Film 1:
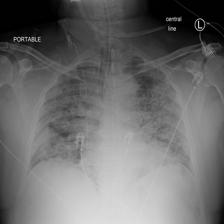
Frontal chest film.
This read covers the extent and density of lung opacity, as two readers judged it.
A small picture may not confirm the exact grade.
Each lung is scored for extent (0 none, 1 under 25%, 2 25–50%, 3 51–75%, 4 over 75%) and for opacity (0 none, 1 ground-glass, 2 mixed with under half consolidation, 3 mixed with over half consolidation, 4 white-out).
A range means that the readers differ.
Right lung extent 4, opacity 3; left lung extent 4, opacity 3. Mean totals: extent 8 of 8, opacity 6 of 8.
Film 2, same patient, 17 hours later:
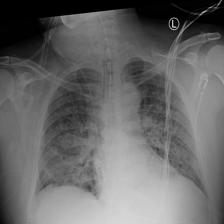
Right lung extent 4, opacity 2; left lung extent 4, opacity 2. Mean totals: extent 8 of 8, opacity 4 of 8.
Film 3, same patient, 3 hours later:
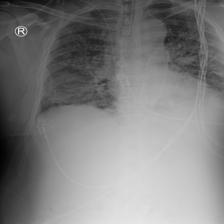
Right lung extent 4, opacity 2; left lung extent 4, opacity 2. Mean totals: extent 8 of 8, opacity 4 of 8.
Note: nasogastric tube present.
Mean total extent is 8 of 8 on both the first and the last film.